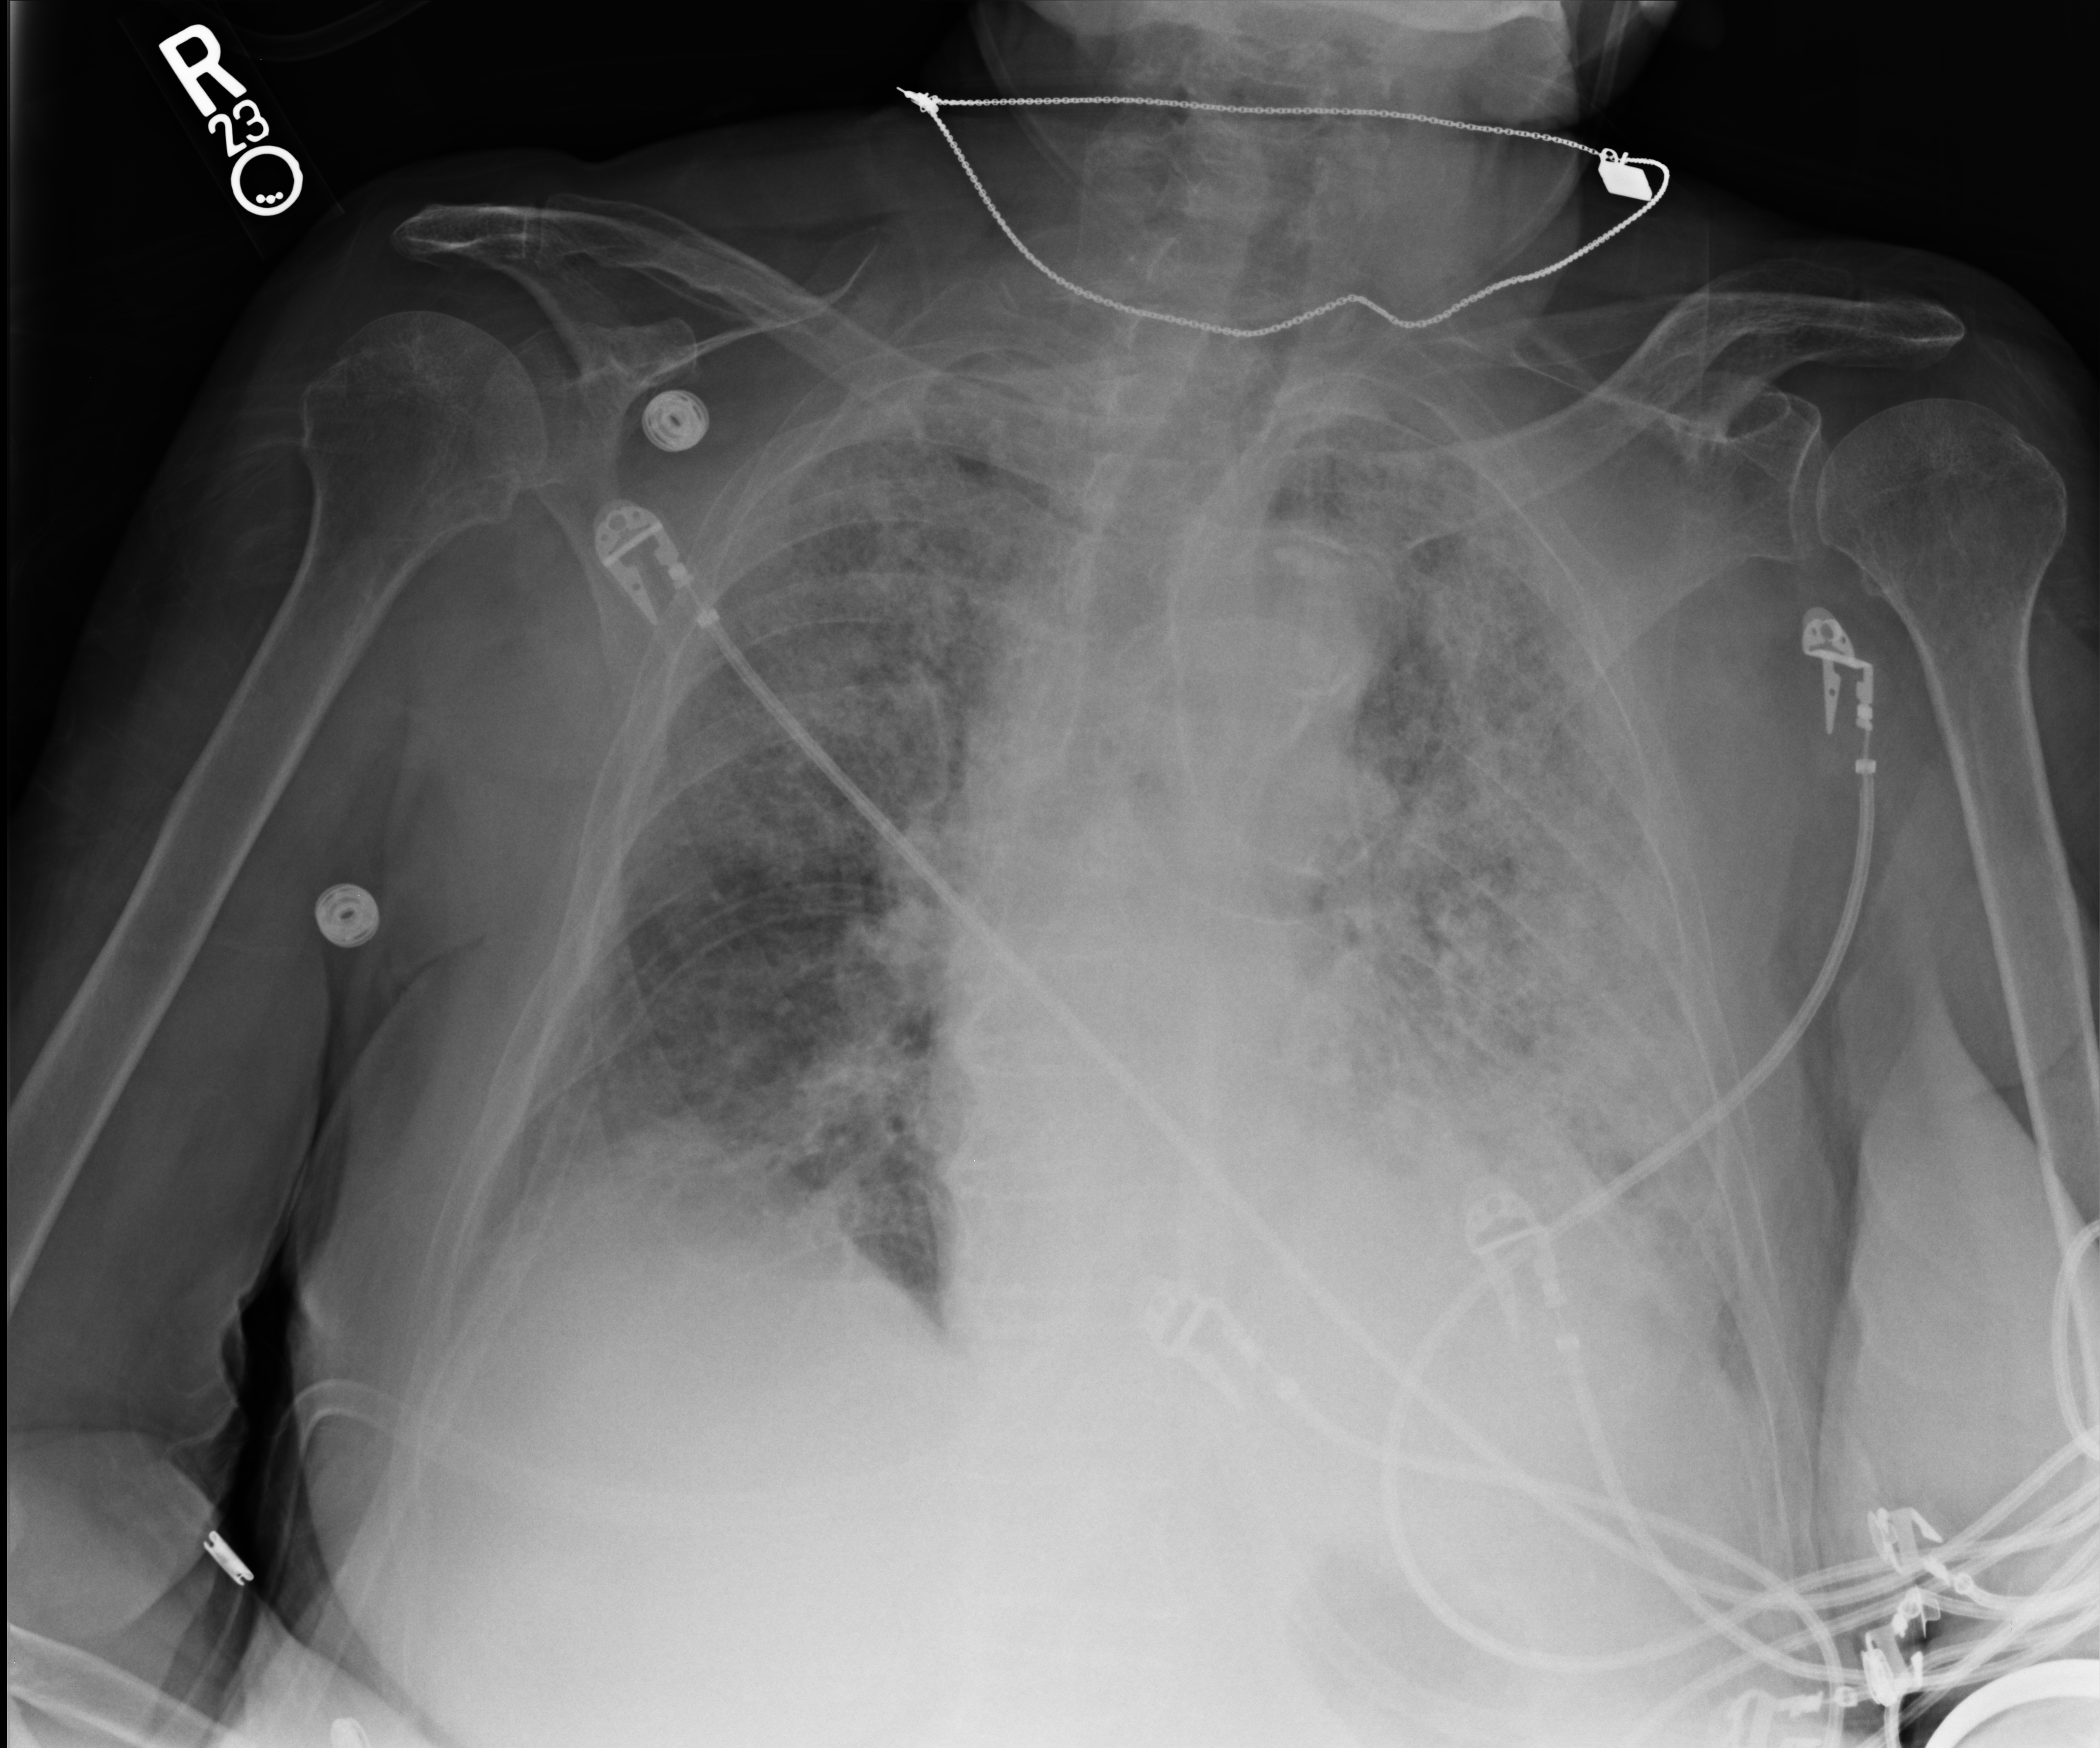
Chest X-ray, frontal view.
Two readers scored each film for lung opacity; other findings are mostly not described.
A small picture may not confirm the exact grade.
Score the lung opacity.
Right lung: one reader saw mixed opacity, mostly ground-glass, involving 51–75%; the other saw ground-glass opacity, involving 51–75%. Left lung: the densest grade of opacity (grade 4, white-out), involving over 75%.